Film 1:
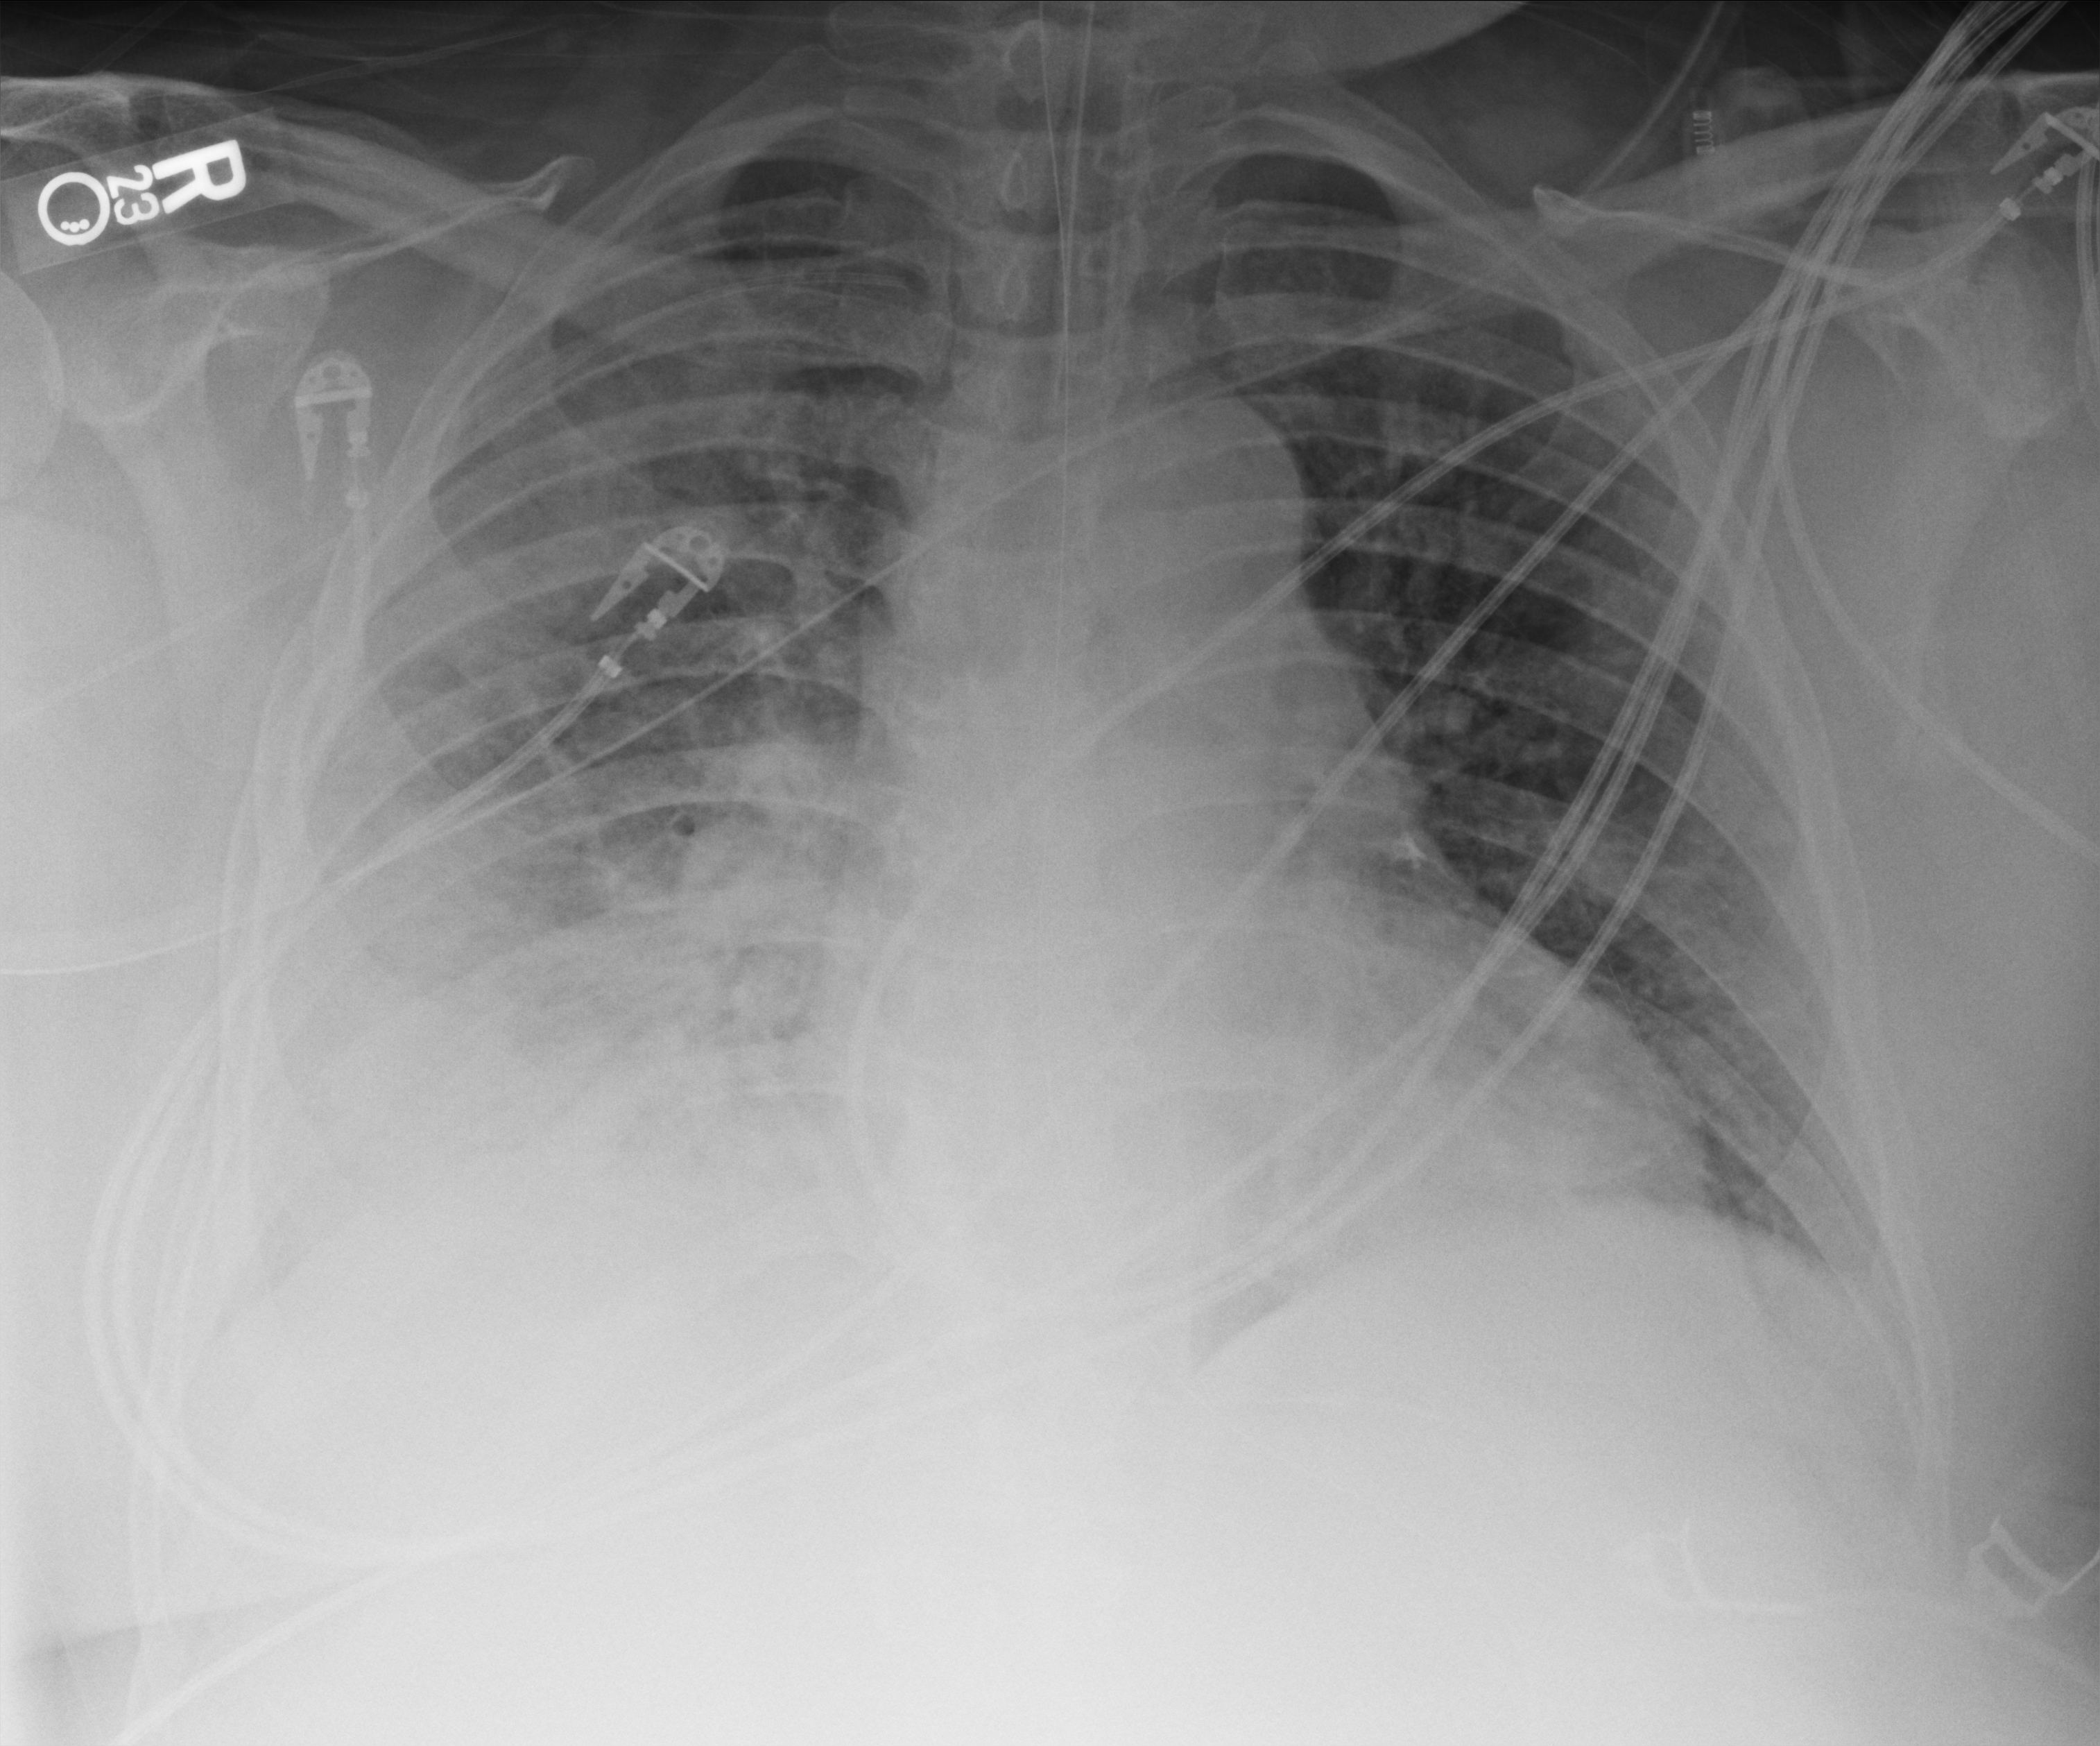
Frontal chest film.
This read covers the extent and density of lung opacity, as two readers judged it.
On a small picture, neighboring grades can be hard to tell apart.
Right lung: mixed opacity, mostly consolidation, involving over 75%. Left lung: one reader saw mixed opacity, mostly ground-glass, involving 25–50%; the other saw ground-glass opacity, involving 25–50%.
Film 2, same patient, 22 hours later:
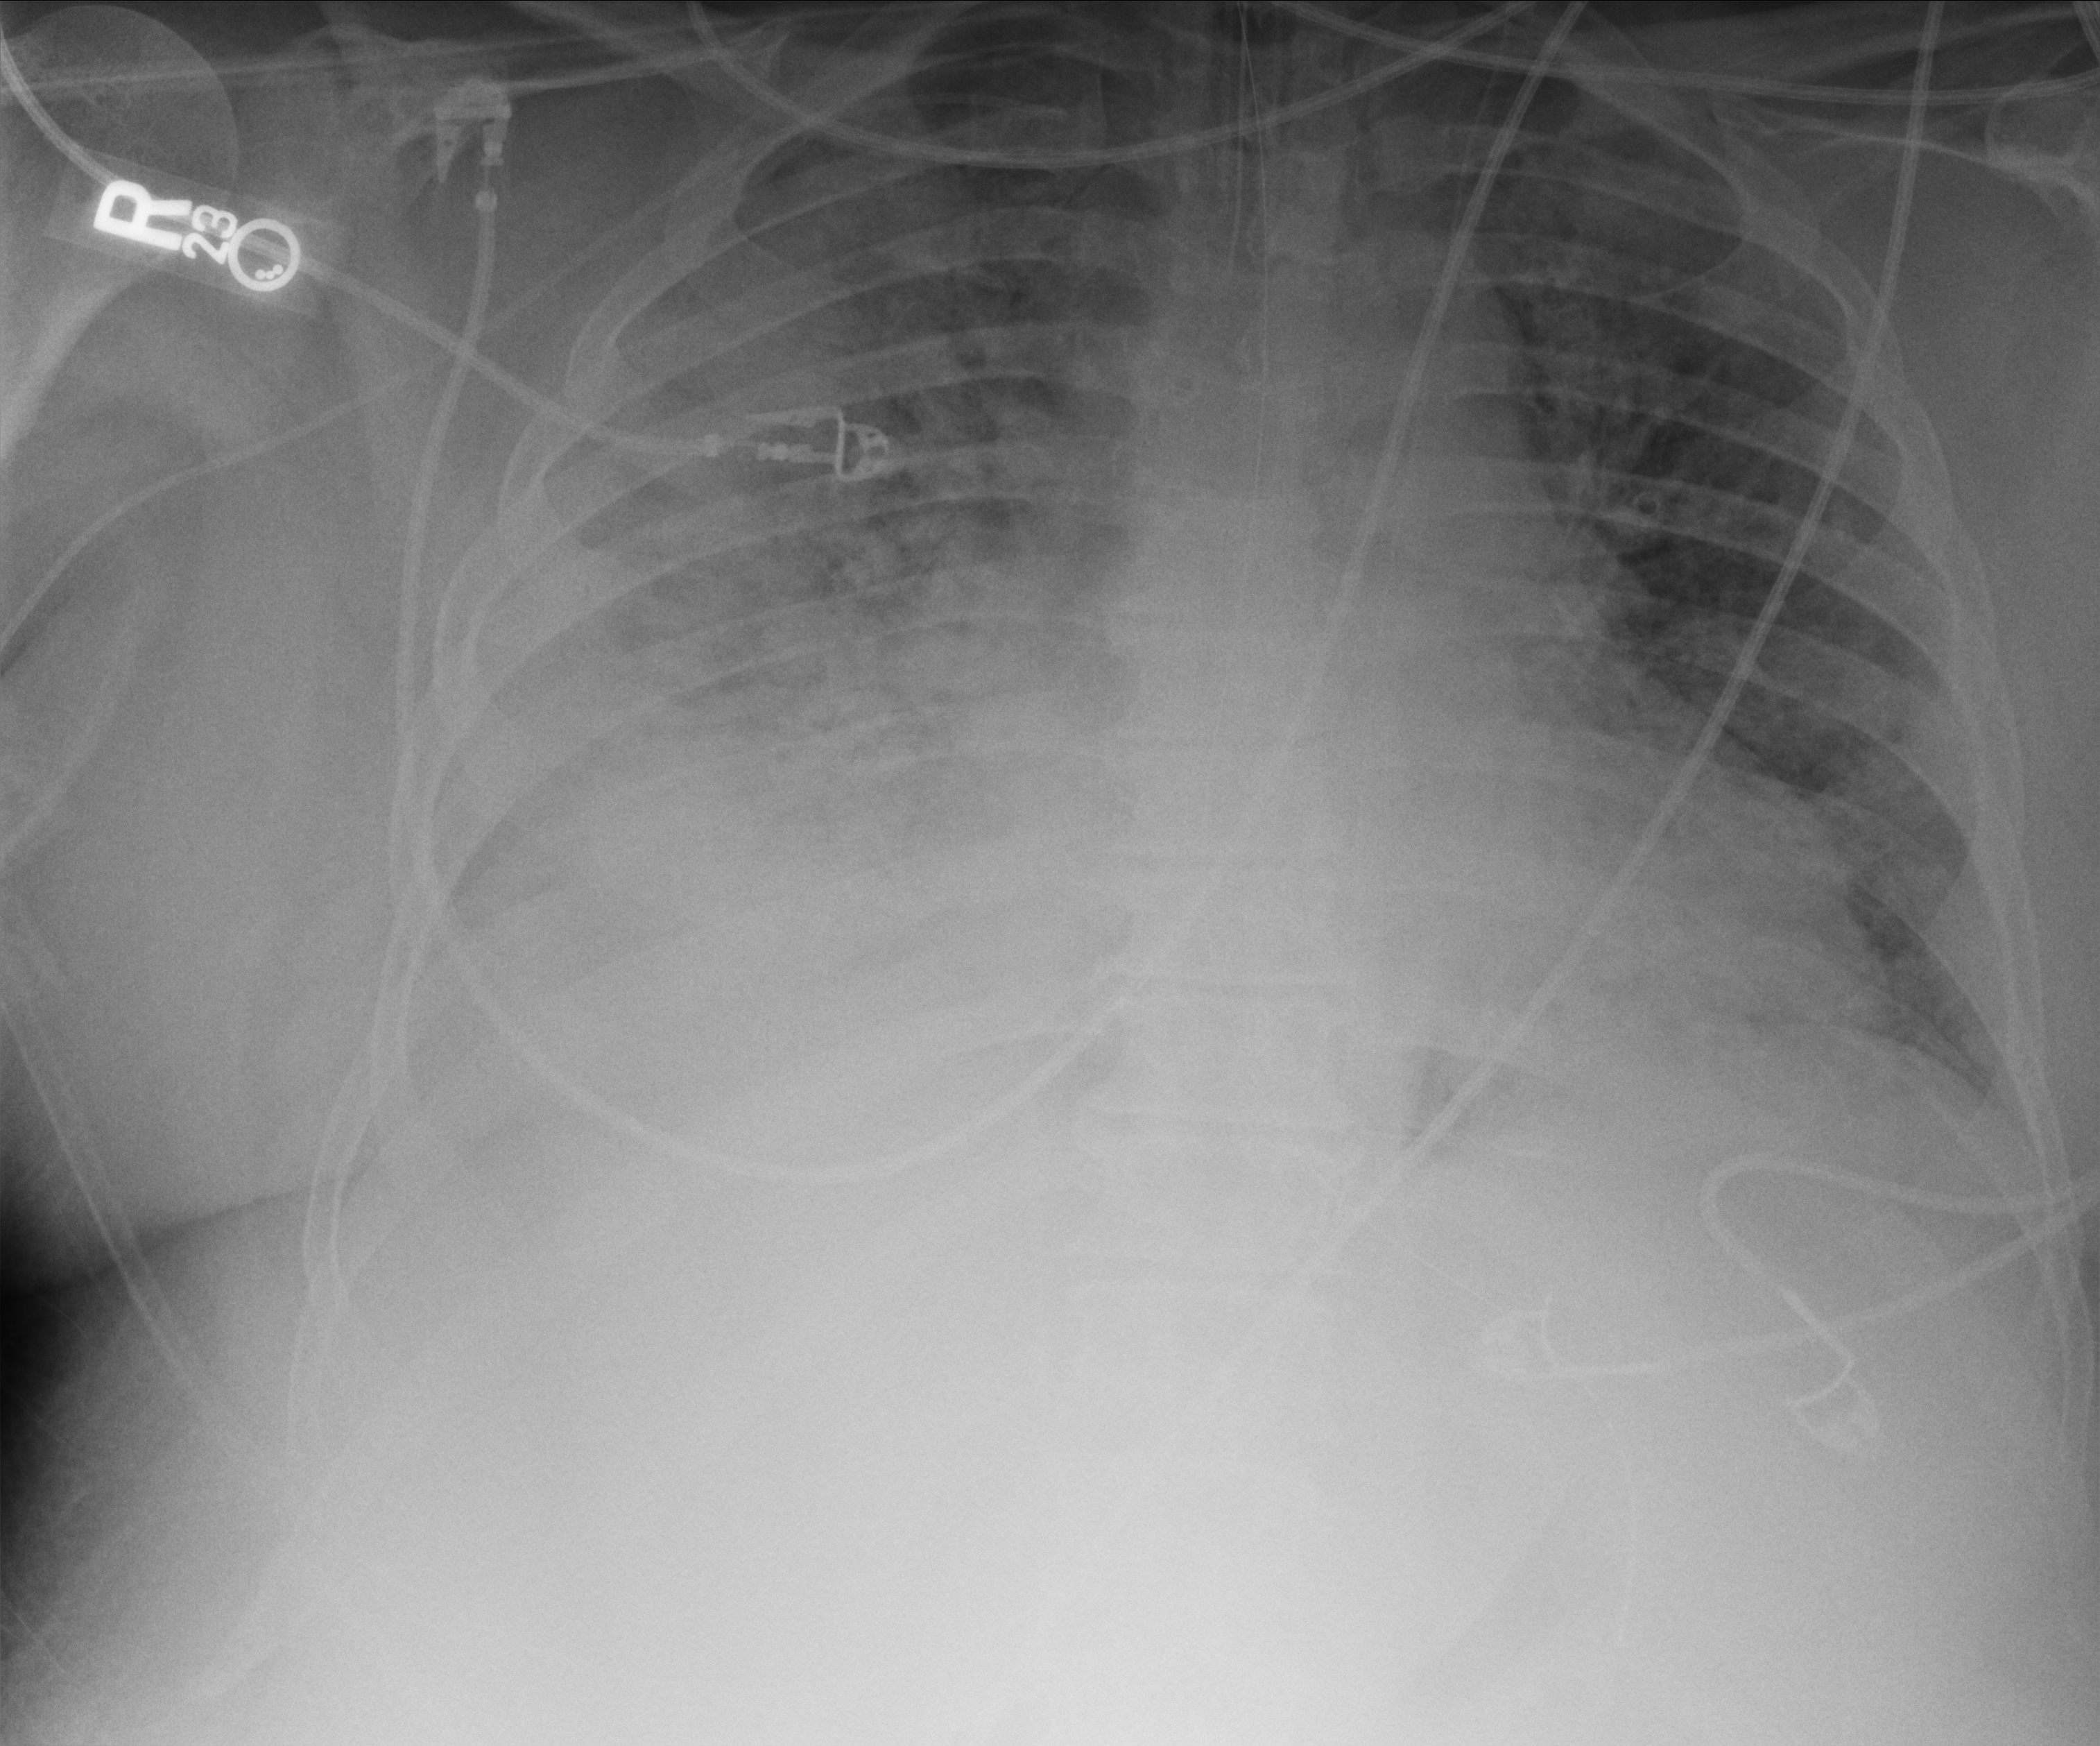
Right lung: one reader saw the densest grade of opacity (grade 4, white-out), involving over 75%; the other saw mixed opacity, mostly consolidation, involving over 75%. Left lung: one reader saw mixed opacity, mostly ground-glass, involving over 75%; the other saw ground-glass opacity, involving 25–50%.
Mean total extent rose from 6 of 8 on the first film to 7 on the last.